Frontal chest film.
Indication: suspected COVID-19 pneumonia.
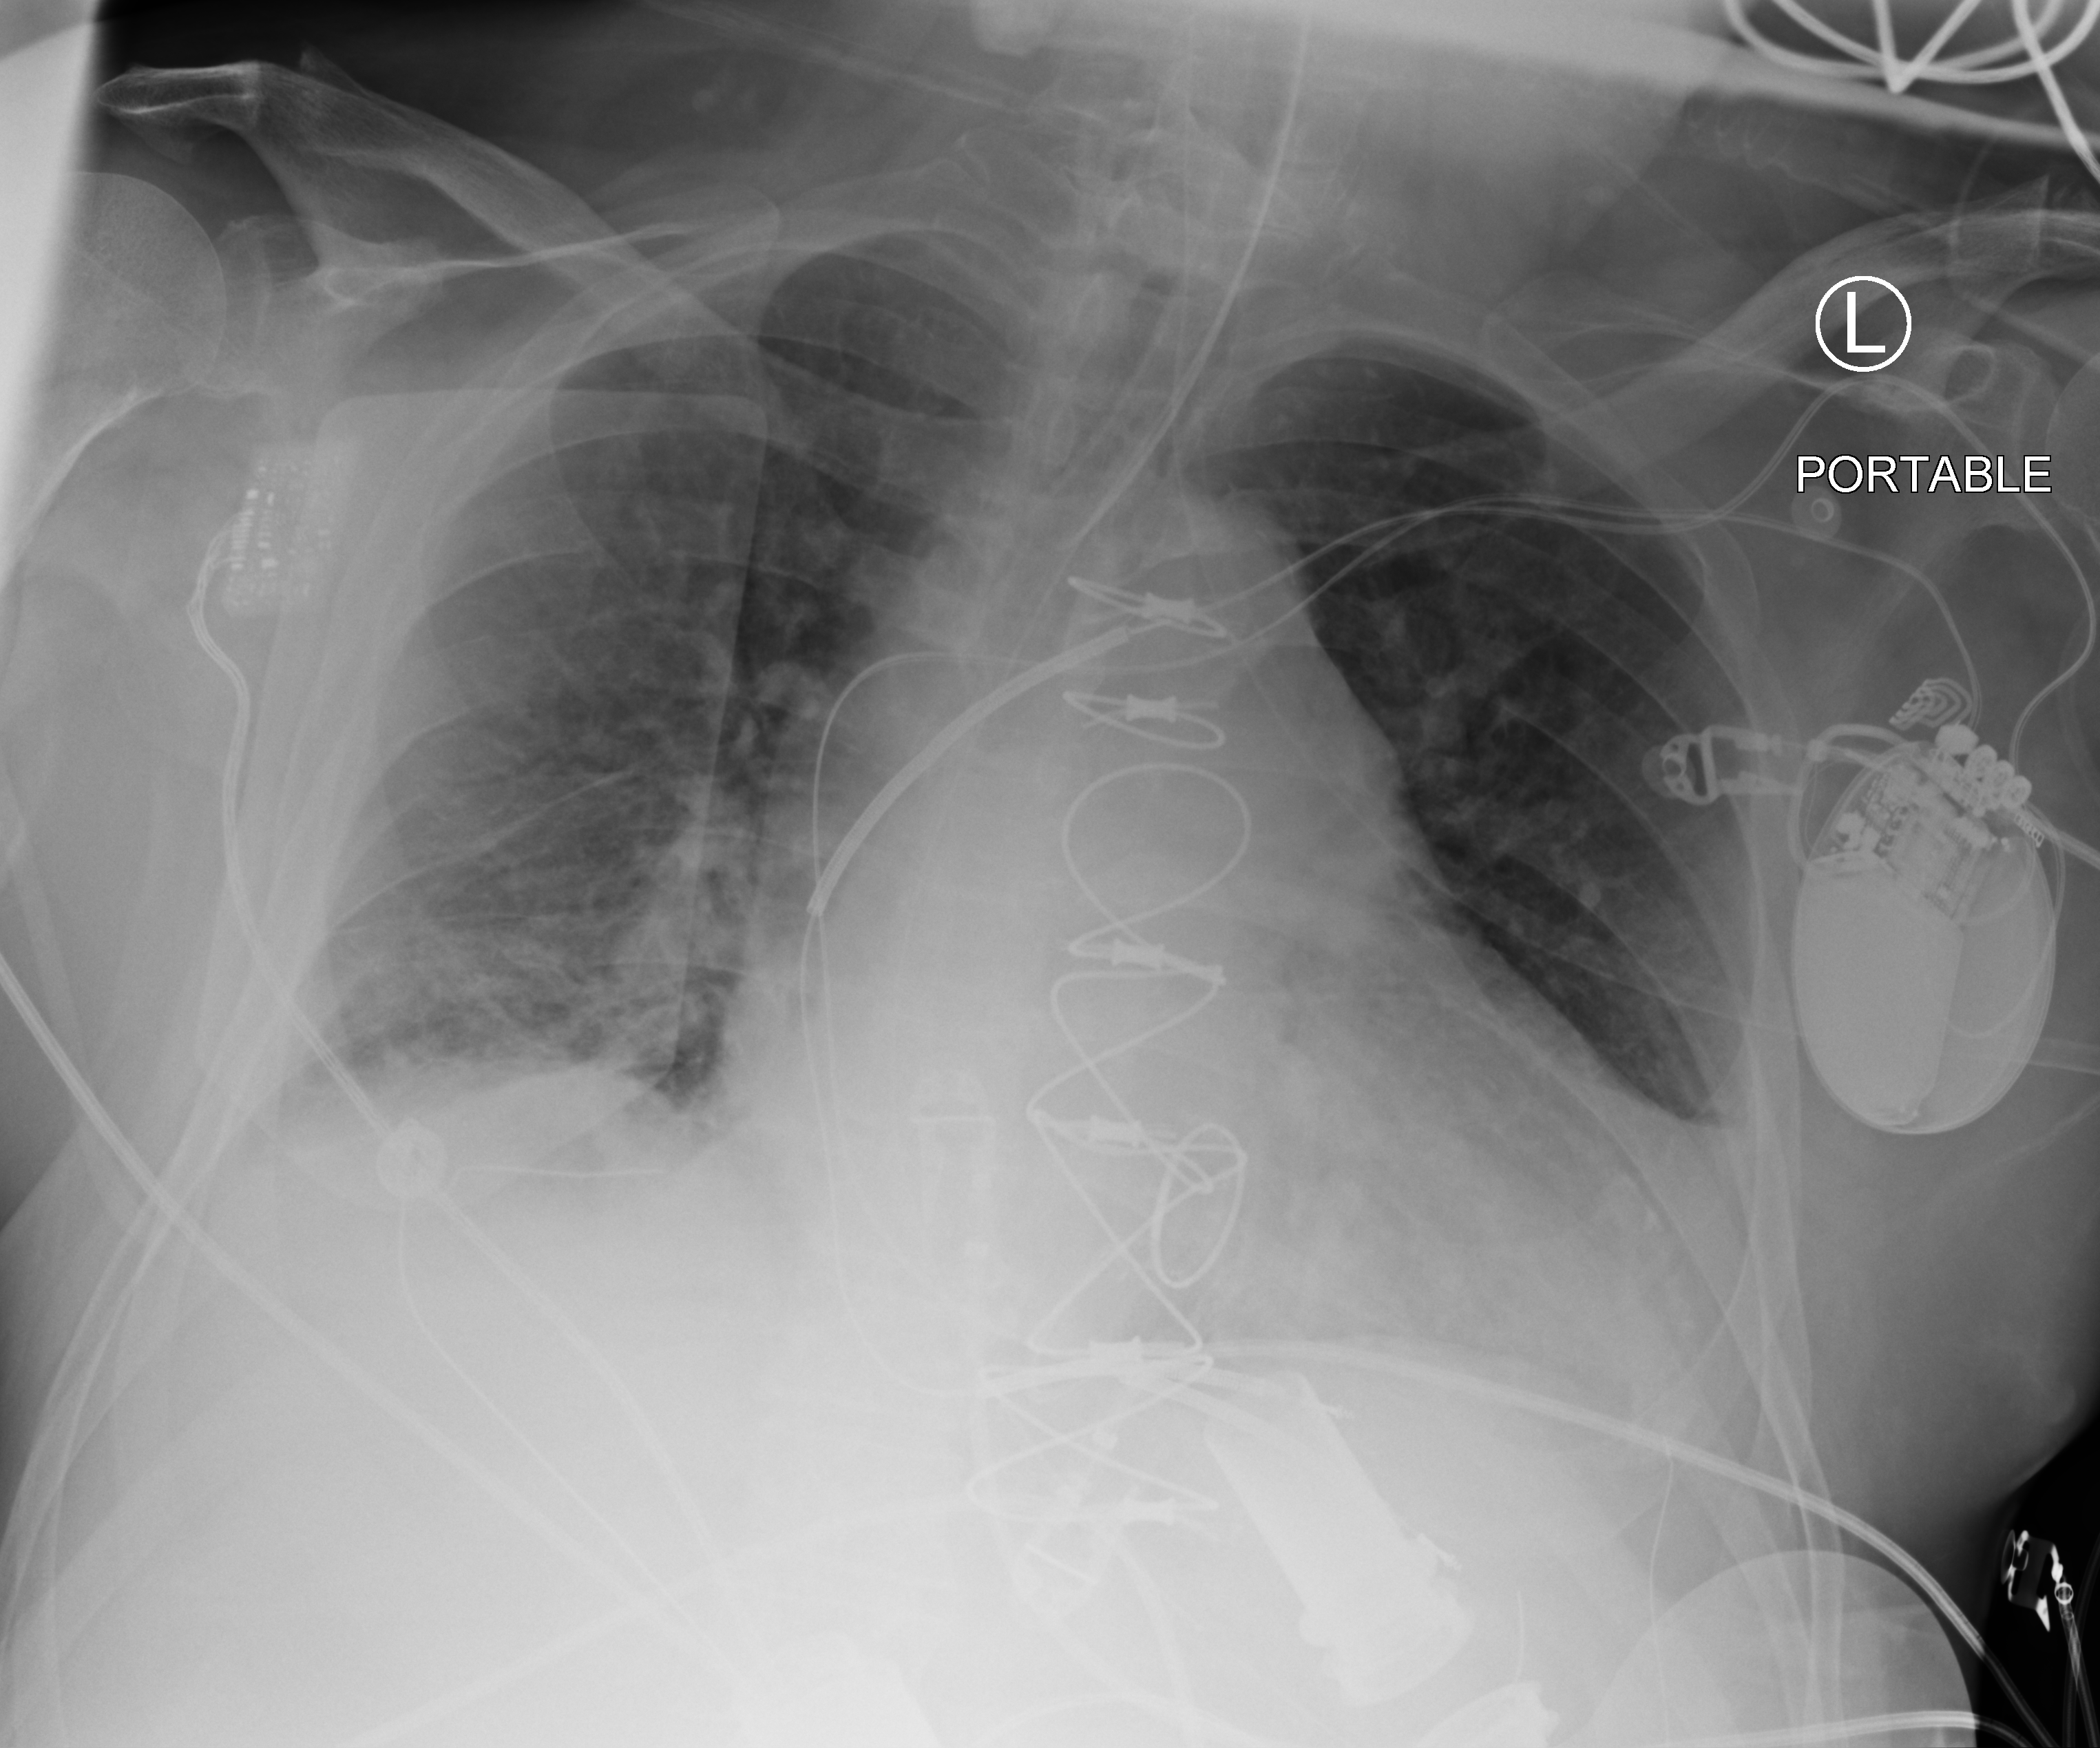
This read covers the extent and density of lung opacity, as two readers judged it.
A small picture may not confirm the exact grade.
Right lung: ground-glass opacity, involving under 25%. Left lung: mixed opacity, mostly ground-glass, involving under 25%.
Note: small bilateral pleural effusions, larger on the left.